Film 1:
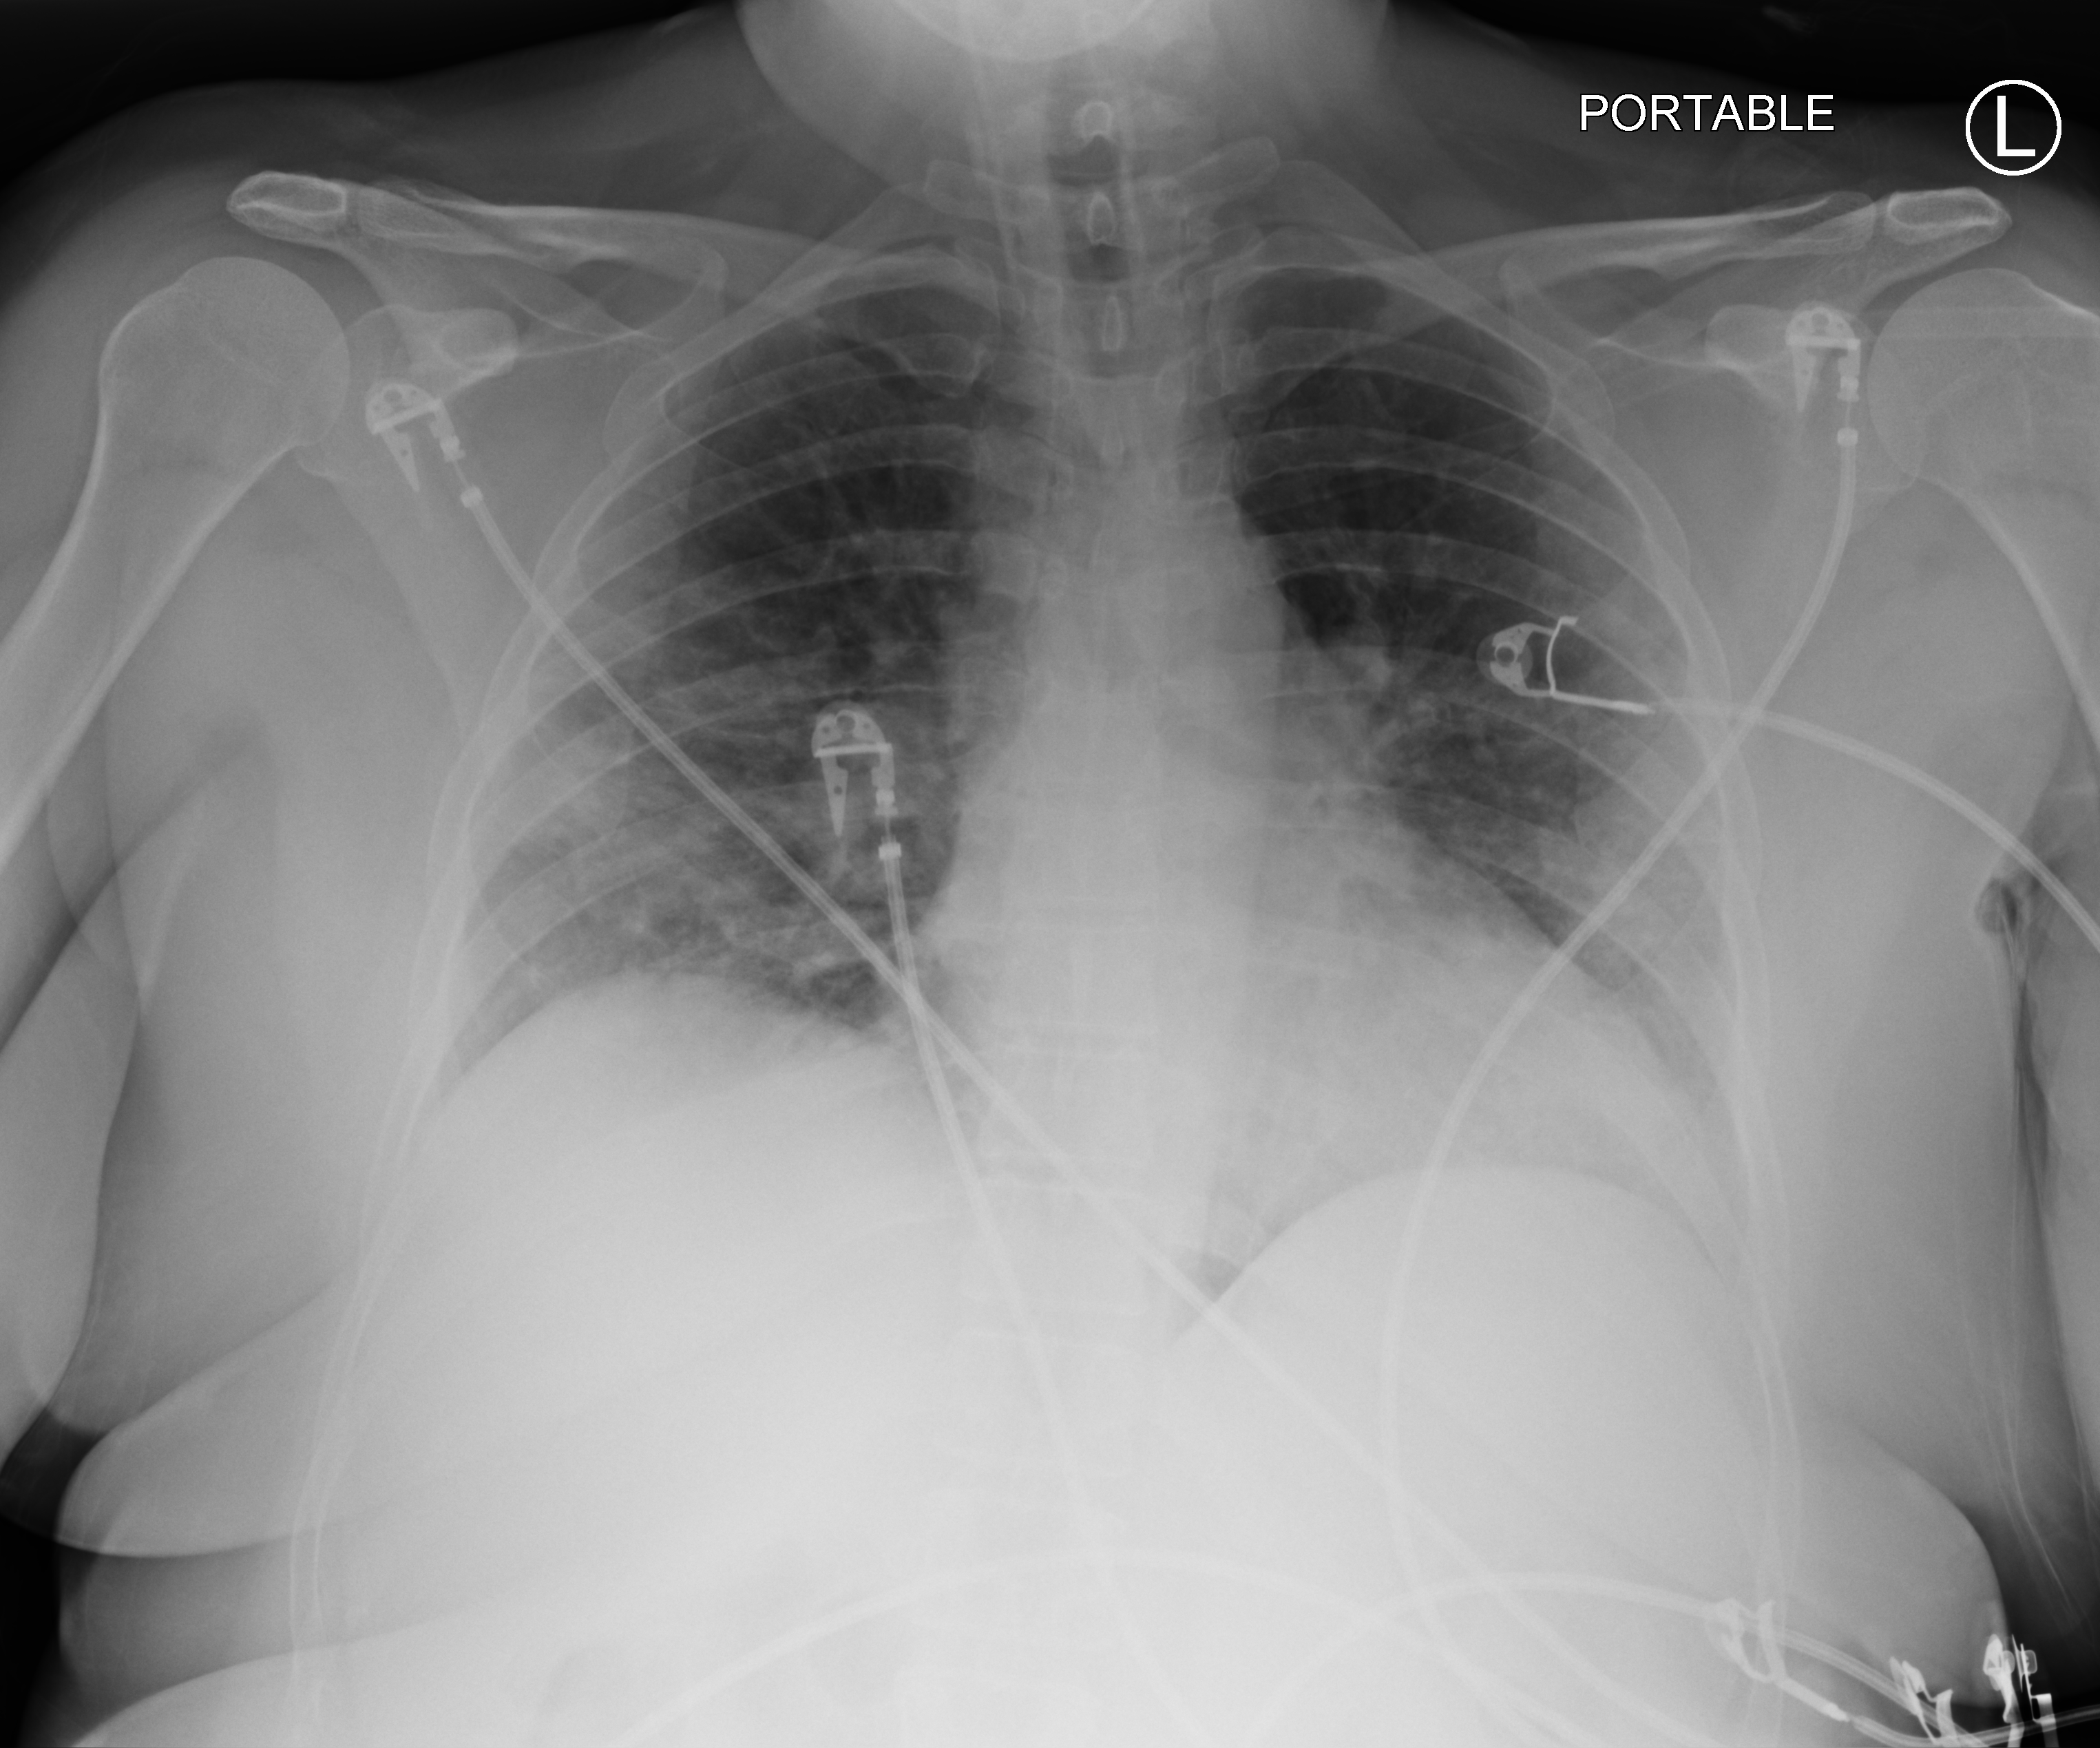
Chest X-ray, frontal view.
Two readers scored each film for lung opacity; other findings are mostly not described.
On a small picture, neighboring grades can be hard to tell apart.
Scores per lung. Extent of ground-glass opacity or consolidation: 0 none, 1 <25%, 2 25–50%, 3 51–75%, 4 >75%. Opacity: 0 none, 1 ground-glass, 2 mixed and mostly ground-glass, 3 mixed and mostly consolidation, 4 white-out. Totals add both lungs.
Reader 1: extent right 2, left 2 (total 4); opacity right 1, left 1 (total 2).
Reader 2: extent right 2, left 2 (total 4); opacity right 2, left 2 (total 4).
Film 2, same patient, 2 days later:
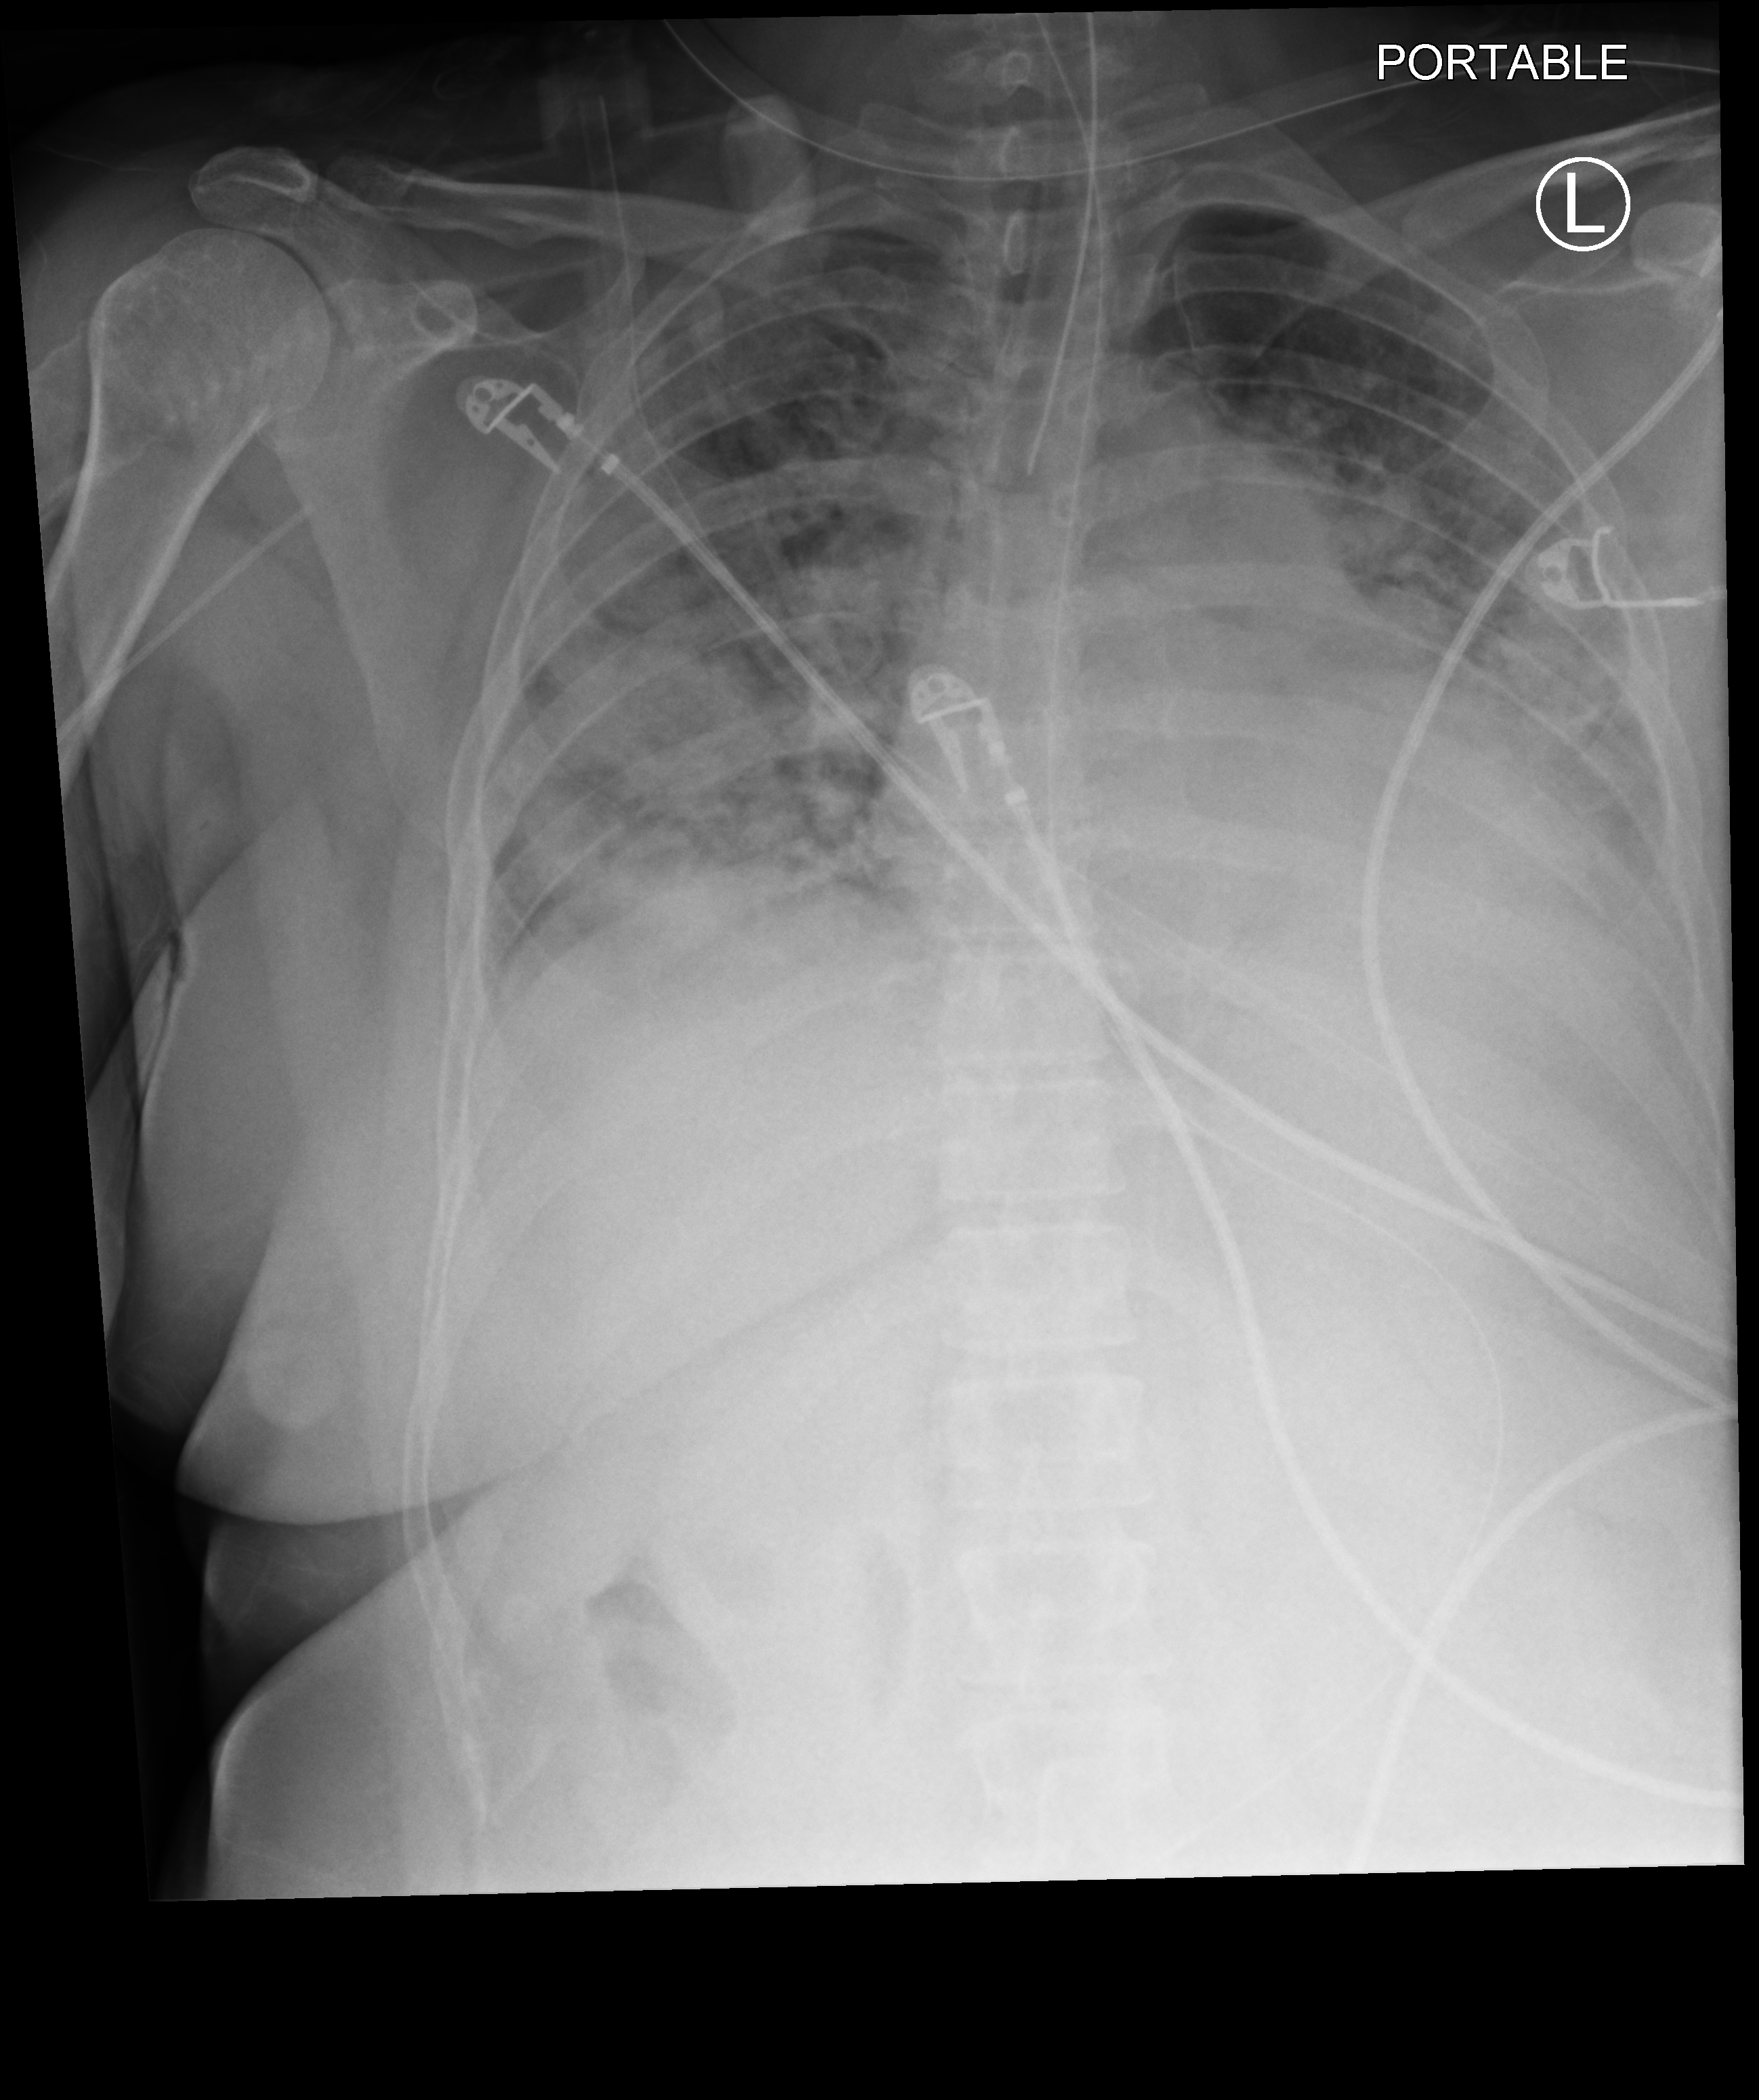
Reader 1: extent right 4, left 3 (total 7); opacity right 3, left 3 (total 6).
Reader 2: extent right 4, left 3 (total 7); opacity right 3, left 3 (total 6).
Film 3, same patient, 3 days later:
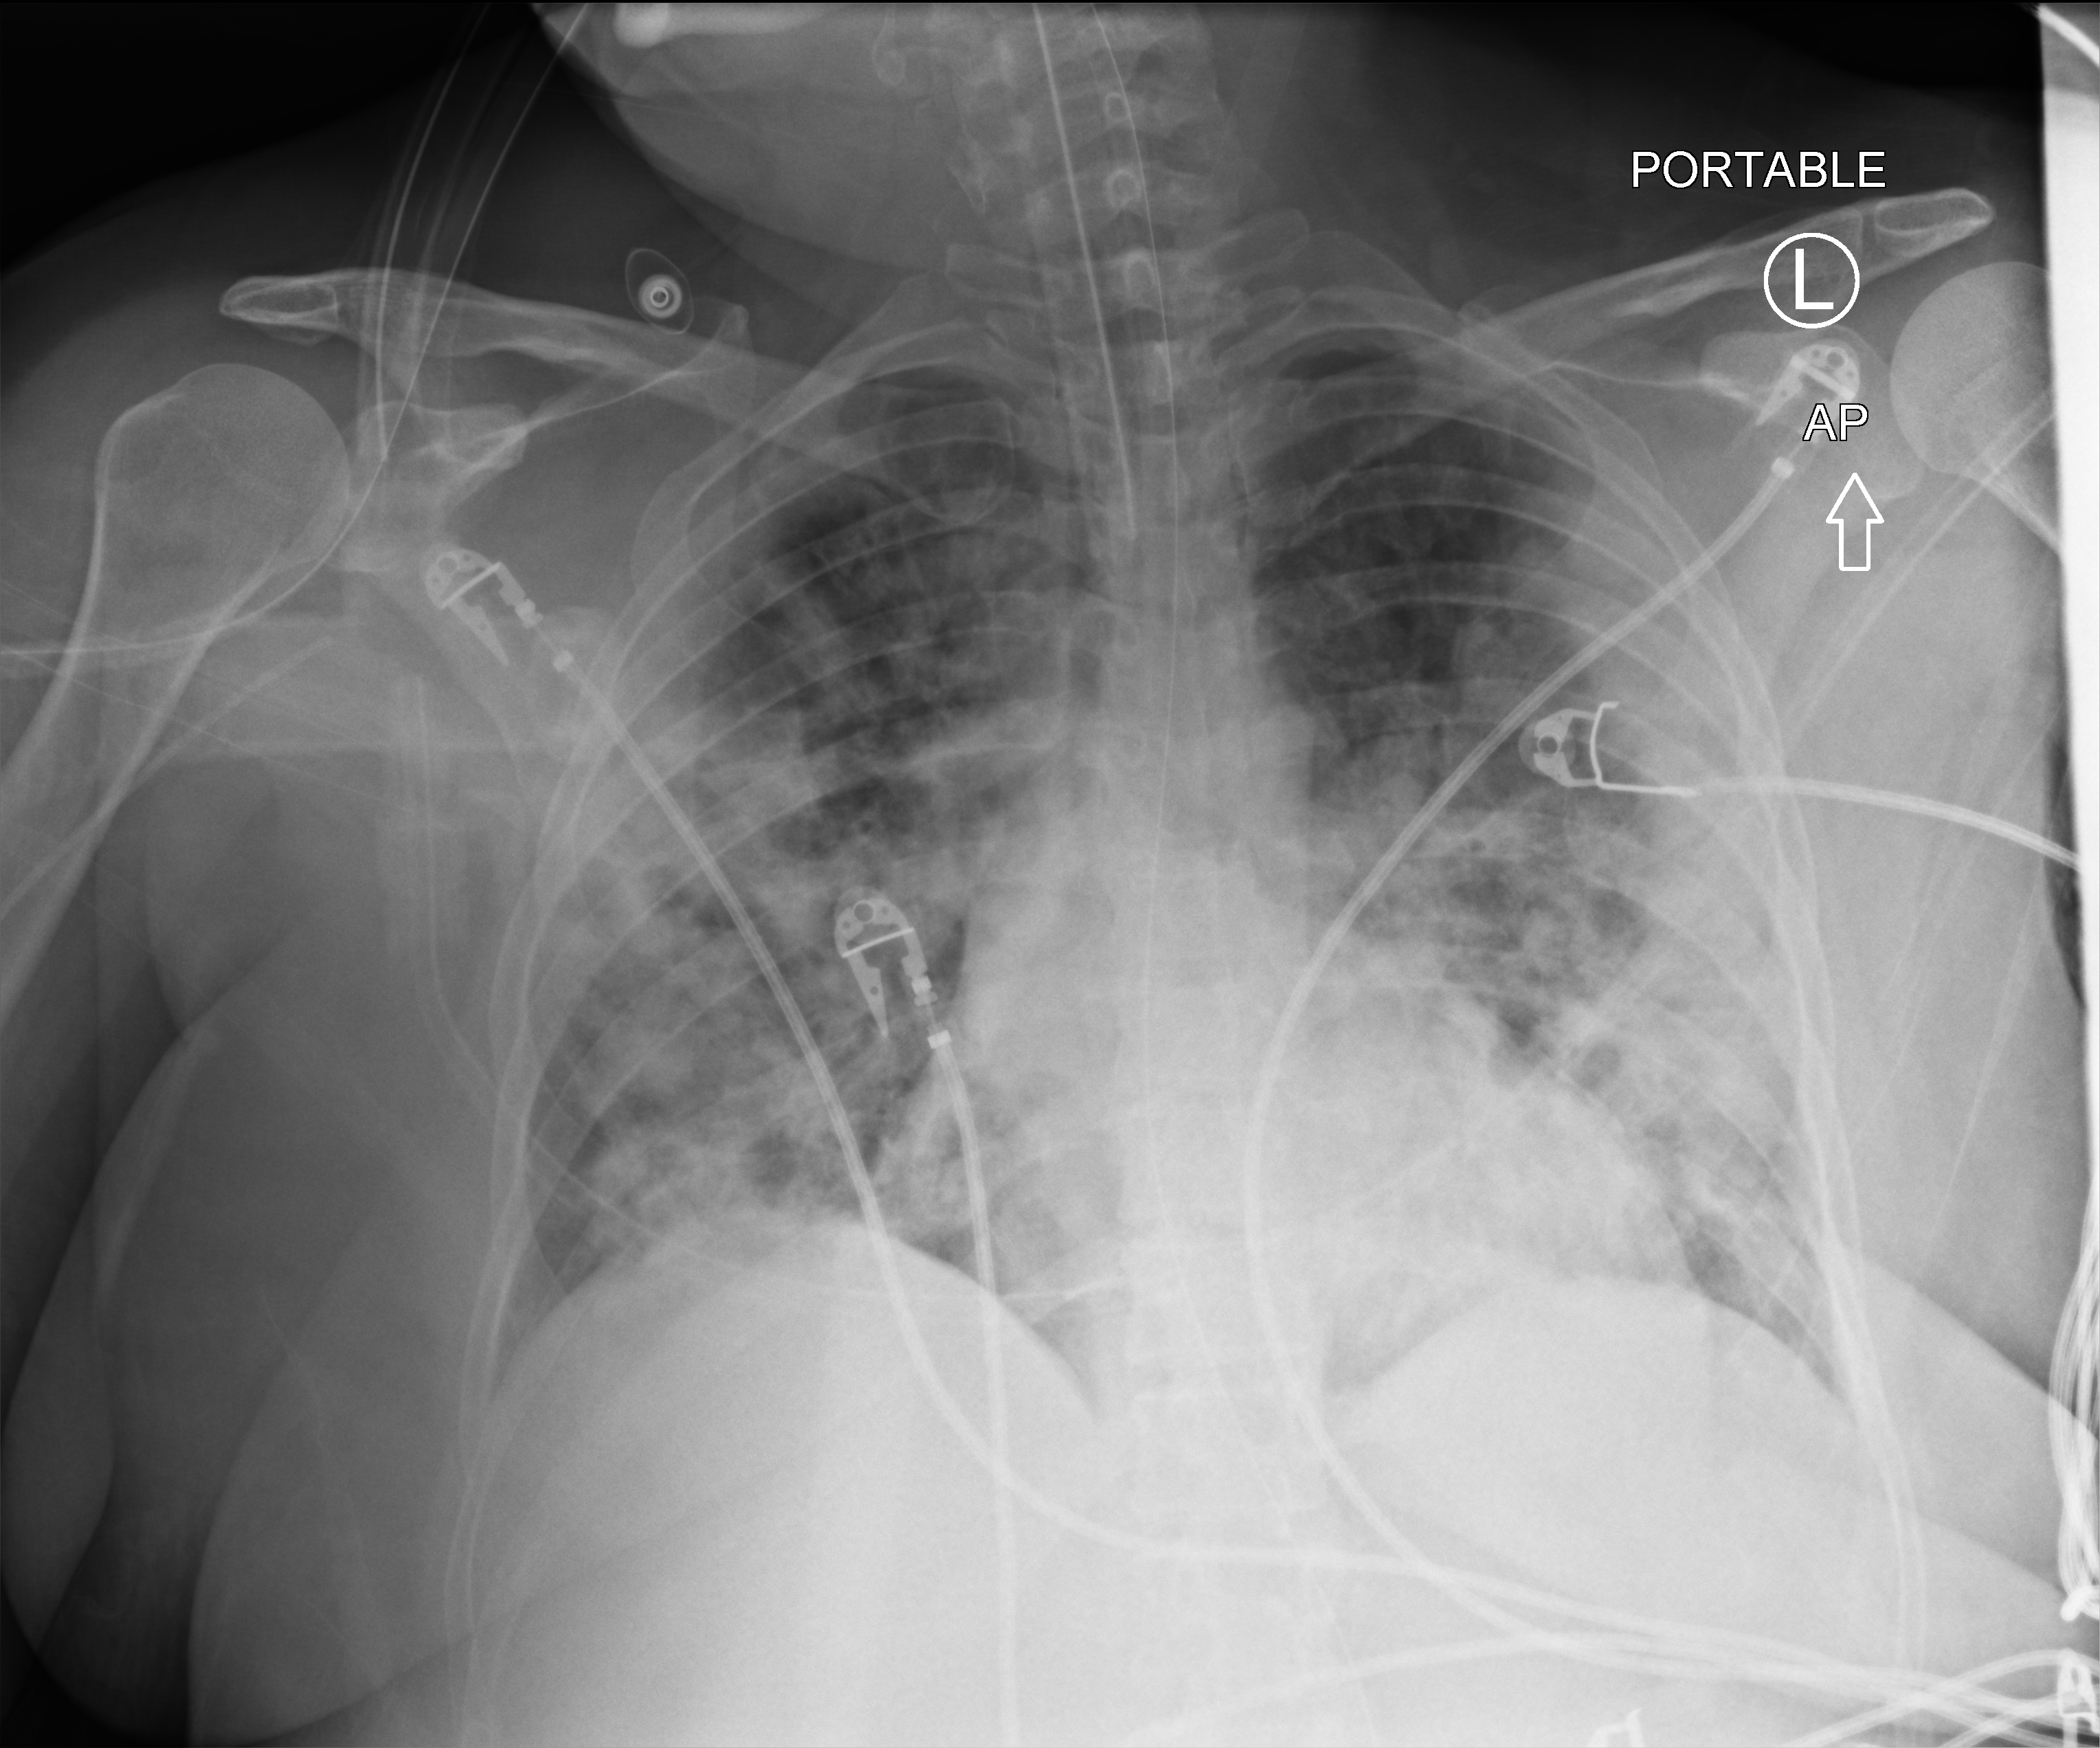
Reader 1: extent right 4, left 3 (total 7); opacity right 3, left 3 (total 6).
Reader 2: extent right 4, left 3 (total 7); opacity right 3, left 3 (total 6).
Mean total extent rose from 4 of 8 on the first film to 7 on the last.